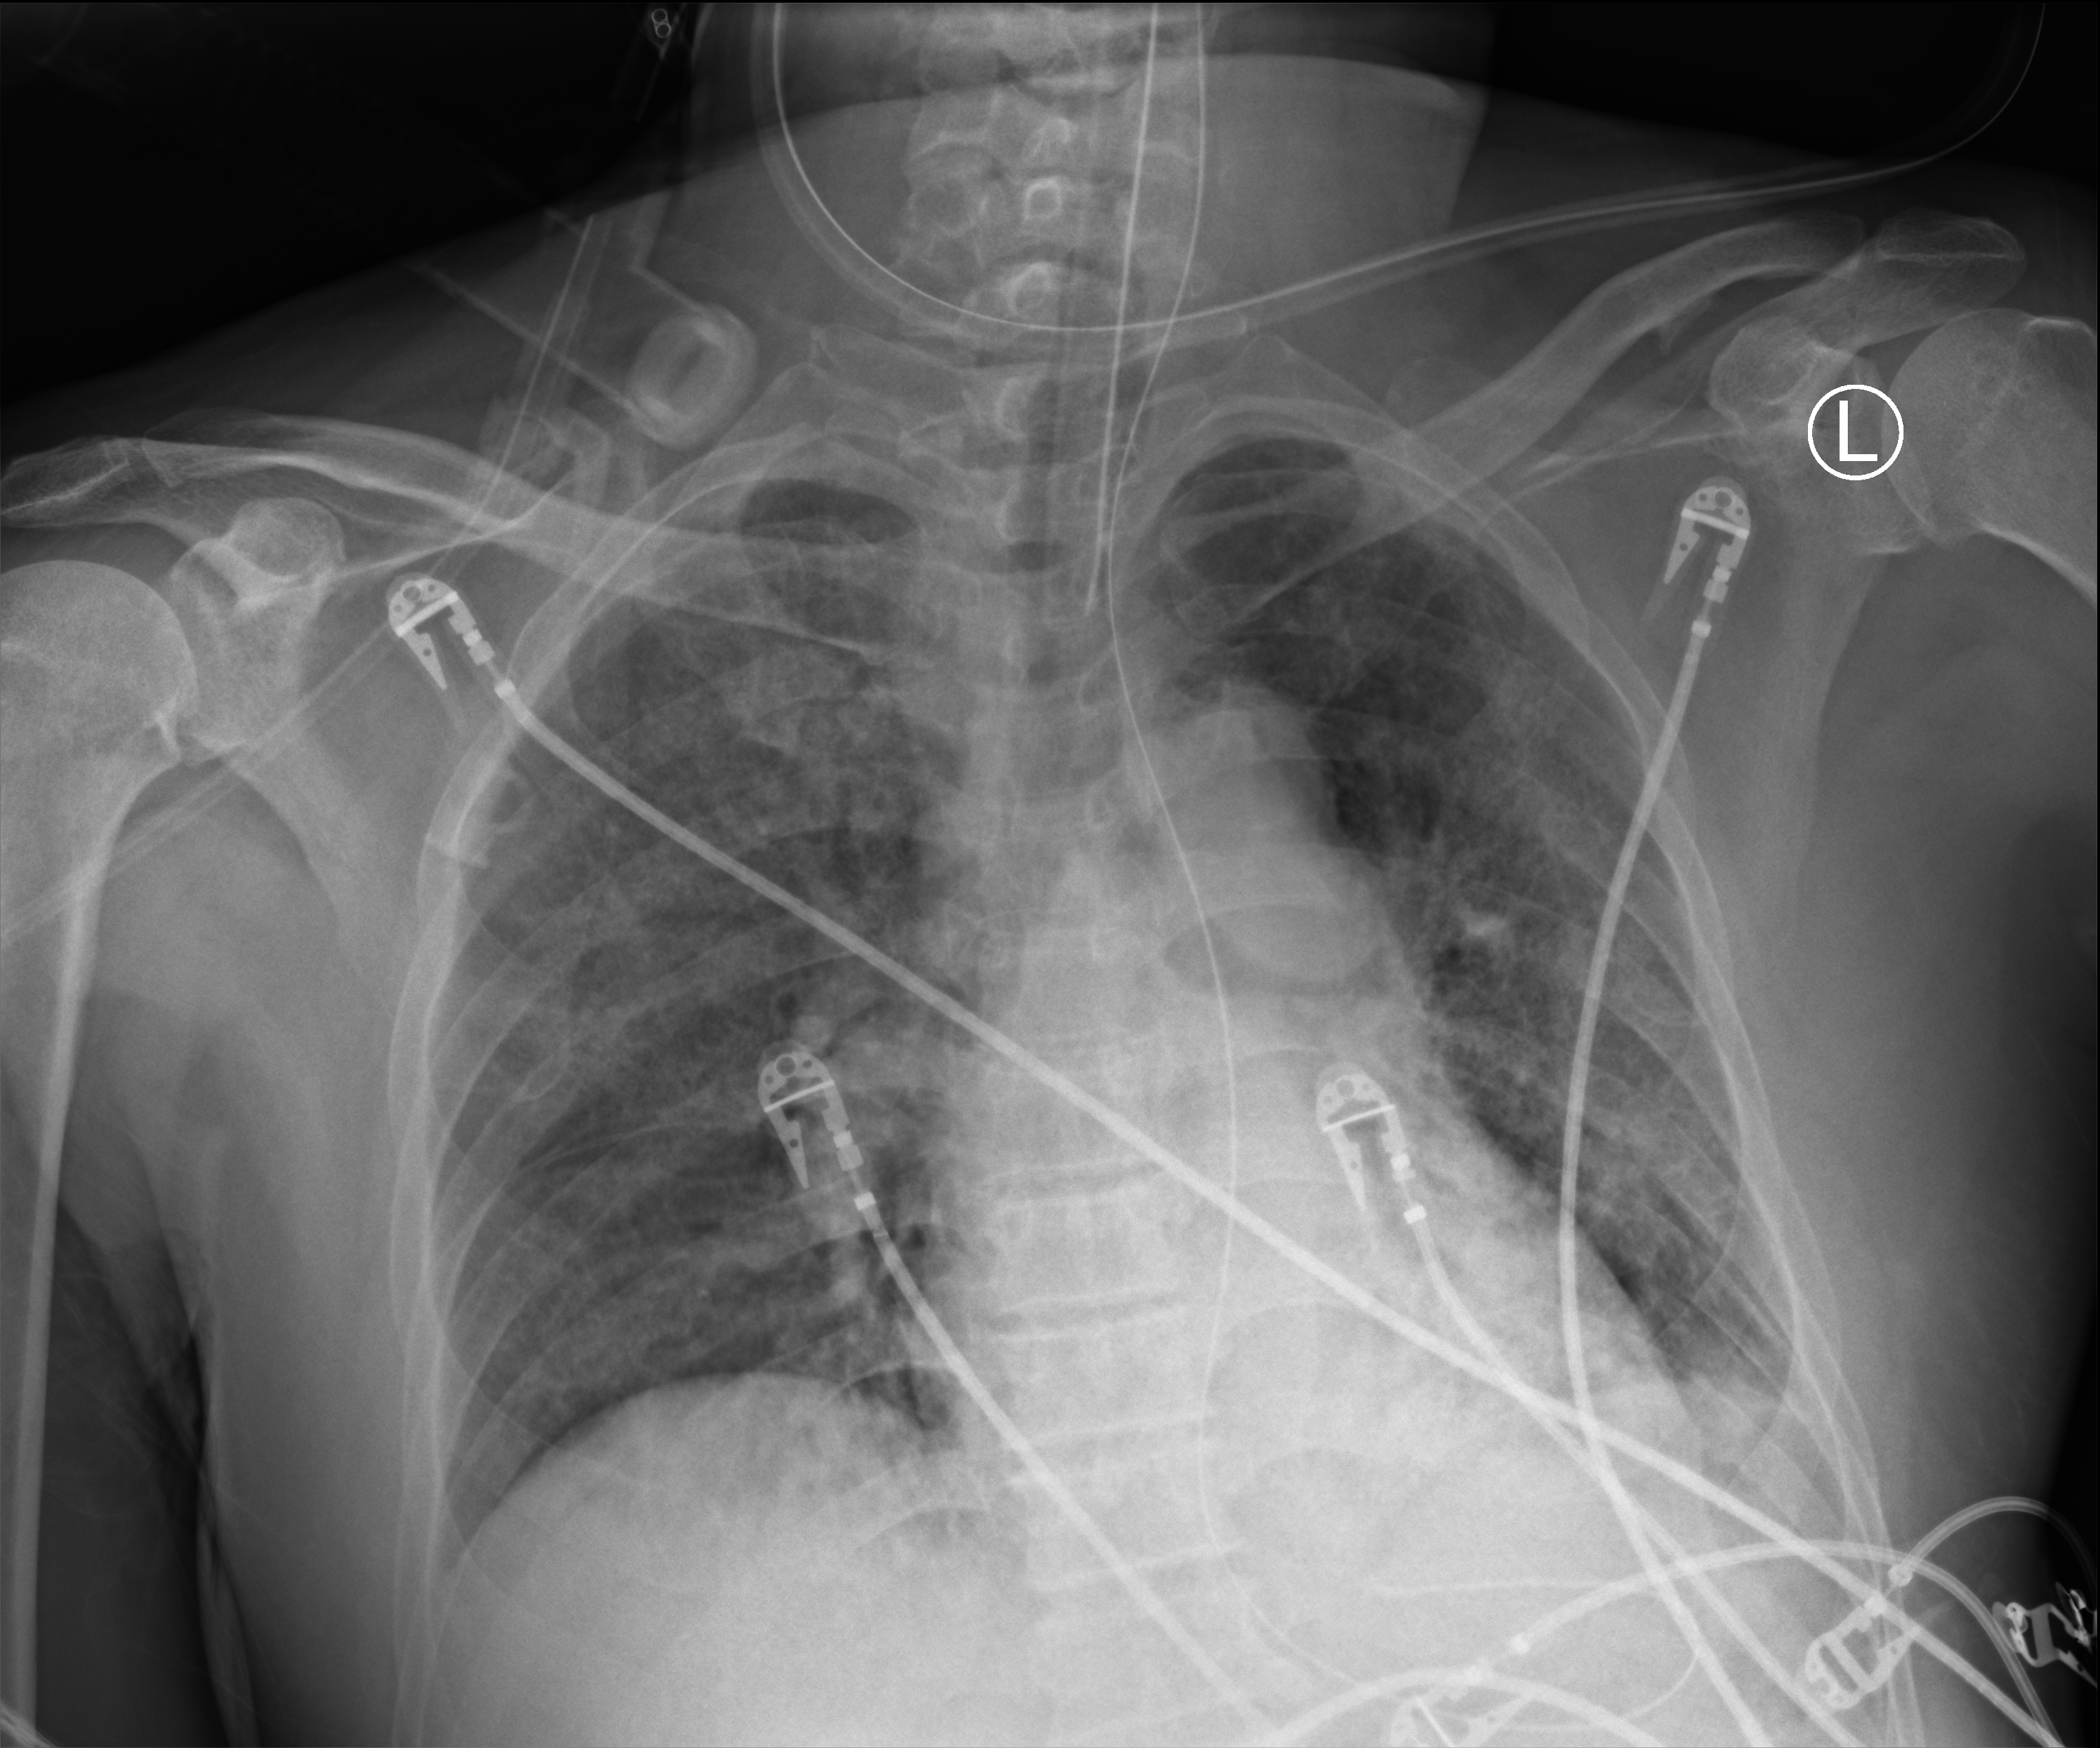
Chest X-ray, frontal view.
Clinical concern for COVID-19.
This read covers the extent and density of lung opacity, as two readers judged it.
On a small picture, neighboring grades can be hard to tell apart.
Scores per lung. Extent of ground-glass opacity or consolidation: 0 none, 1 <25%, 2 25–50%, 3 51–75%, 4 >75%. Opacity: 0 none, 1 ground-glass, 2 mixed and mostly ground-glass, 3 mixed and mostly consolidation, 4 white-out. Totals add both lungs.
{"reads": [{"right_extent": 4, "right_opacity": 1, "left_extent": 3, "left_opacity": 1}, {"right_extent": 2, "right_opacity": 1, "left_extent": 3, "left_opacity": 2}]}